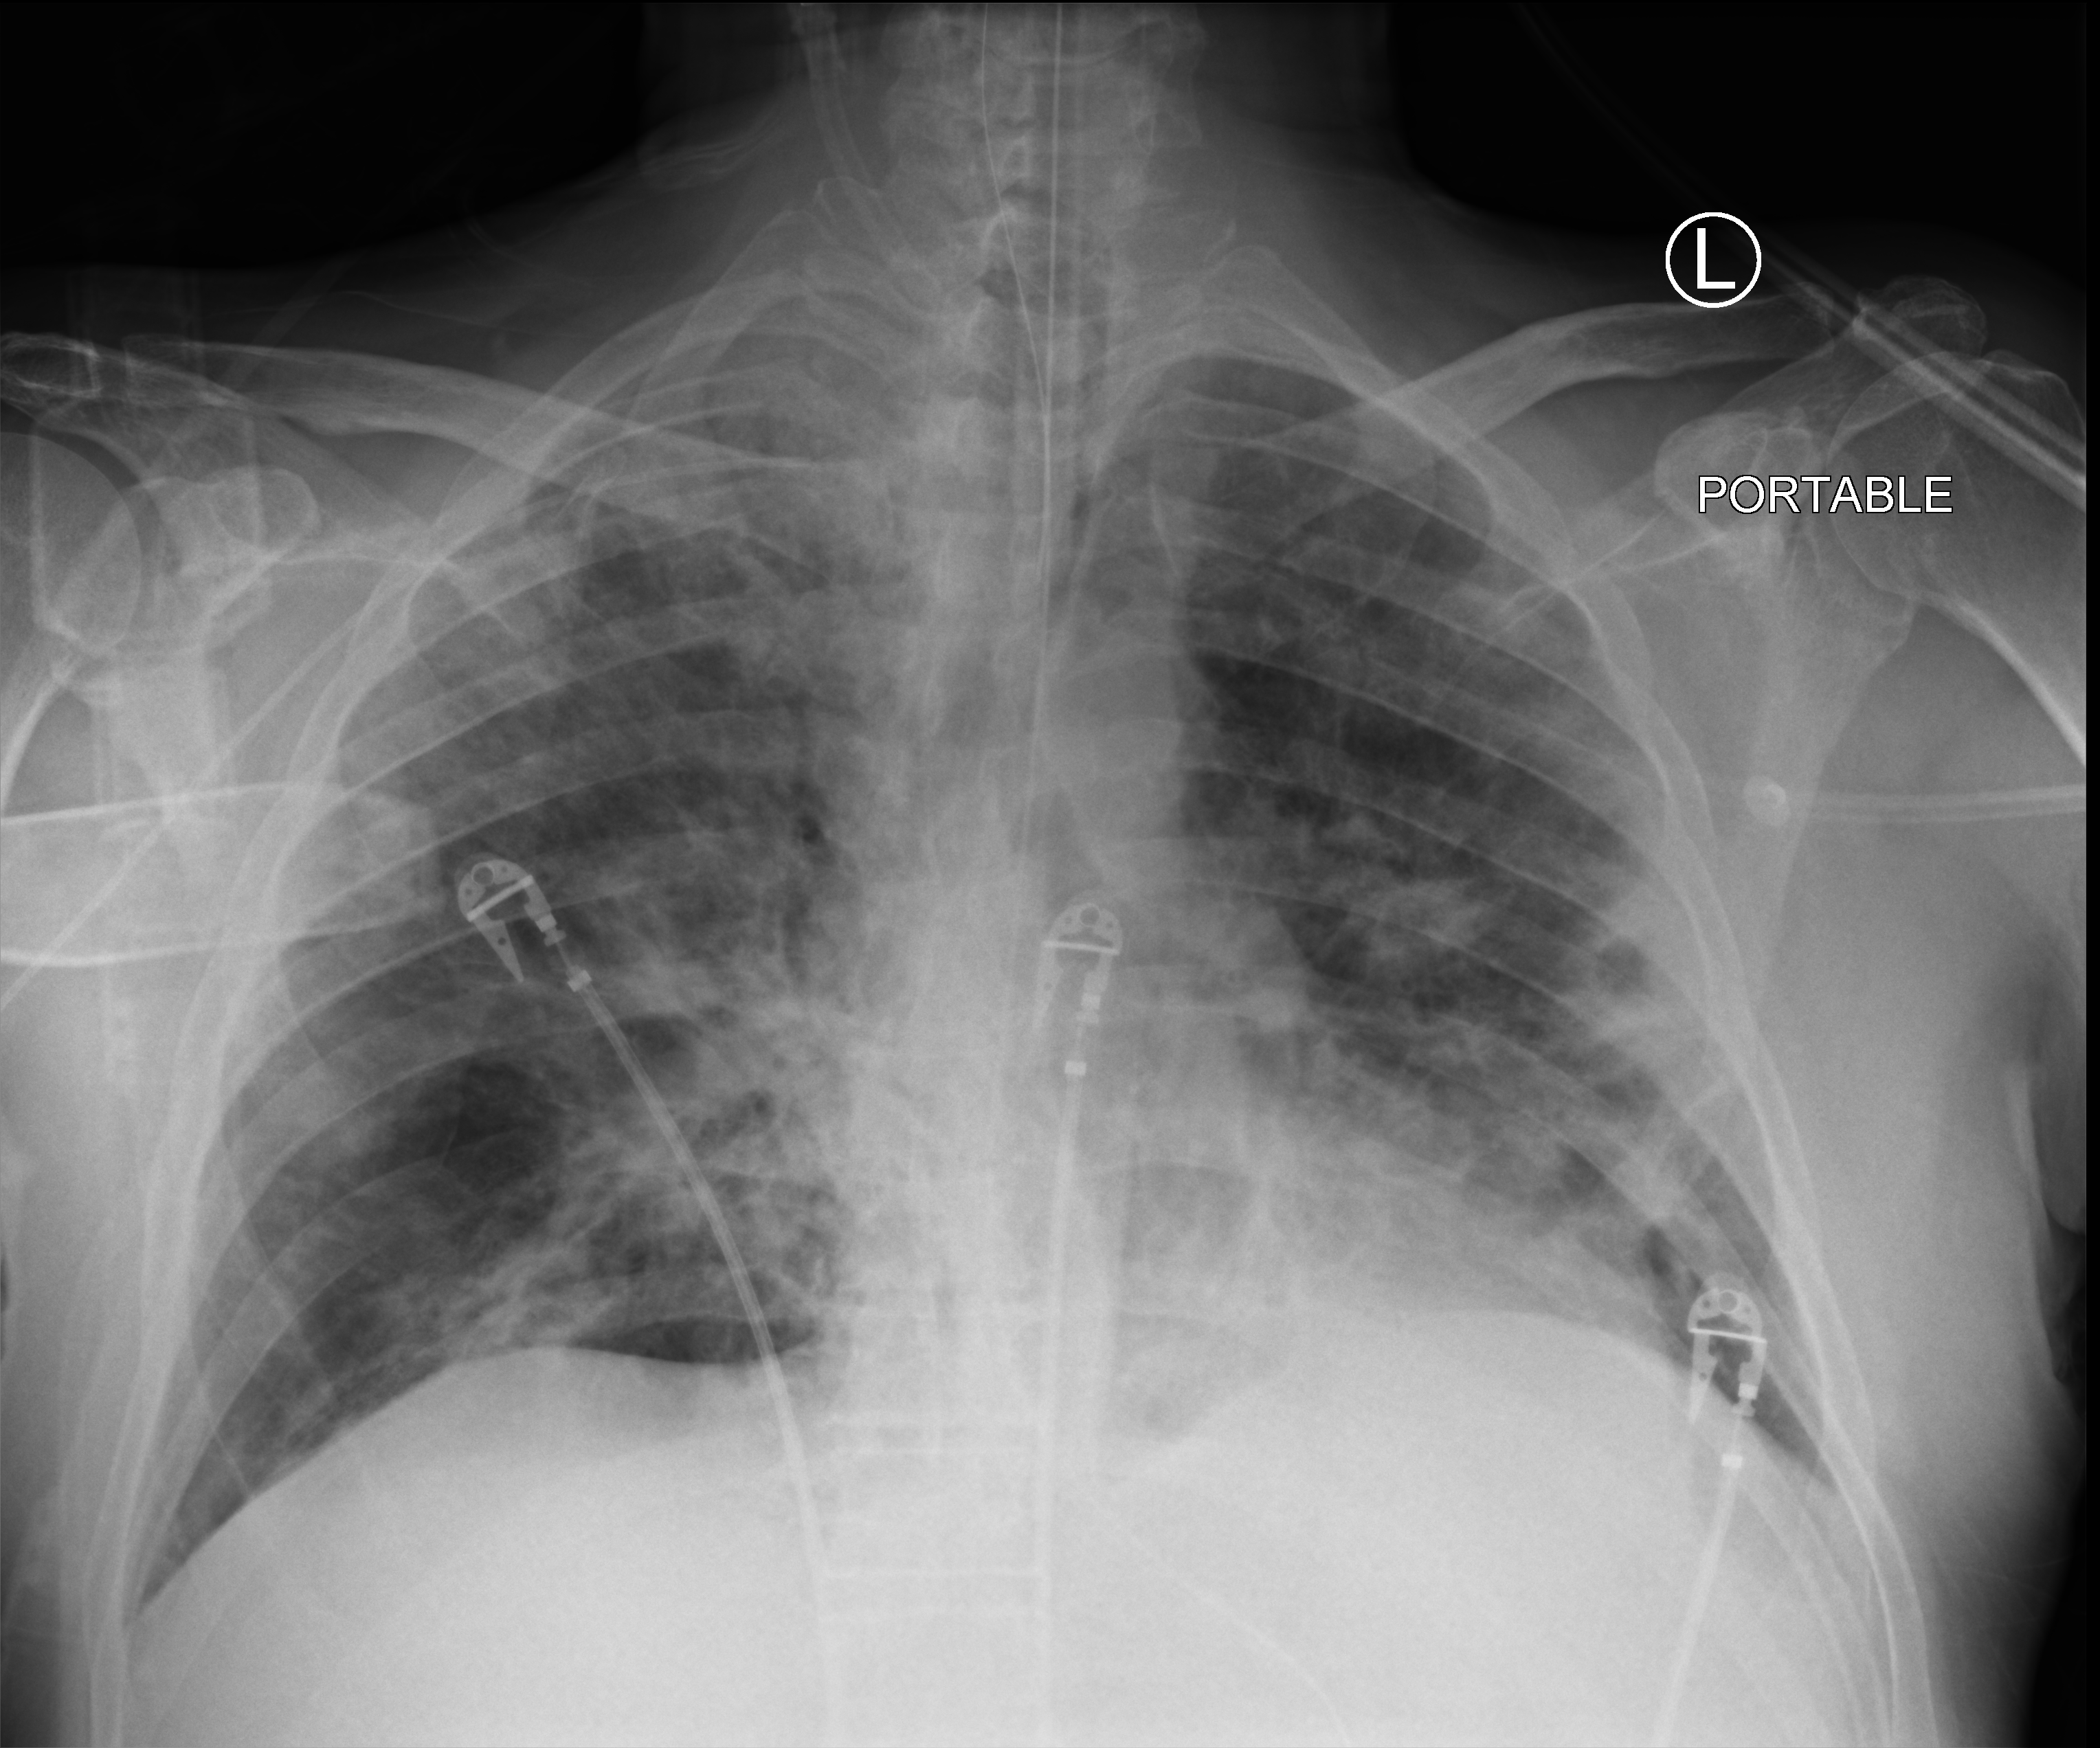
Frontal chest radiograph.
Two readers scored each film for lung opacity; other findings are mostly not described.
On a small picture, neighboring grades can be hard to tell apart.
Right lung: mixed opacity, mostly ground-glass, involving over 75%. Left lung: mixed opacity, mostly ground-glass, involving 51–75%.